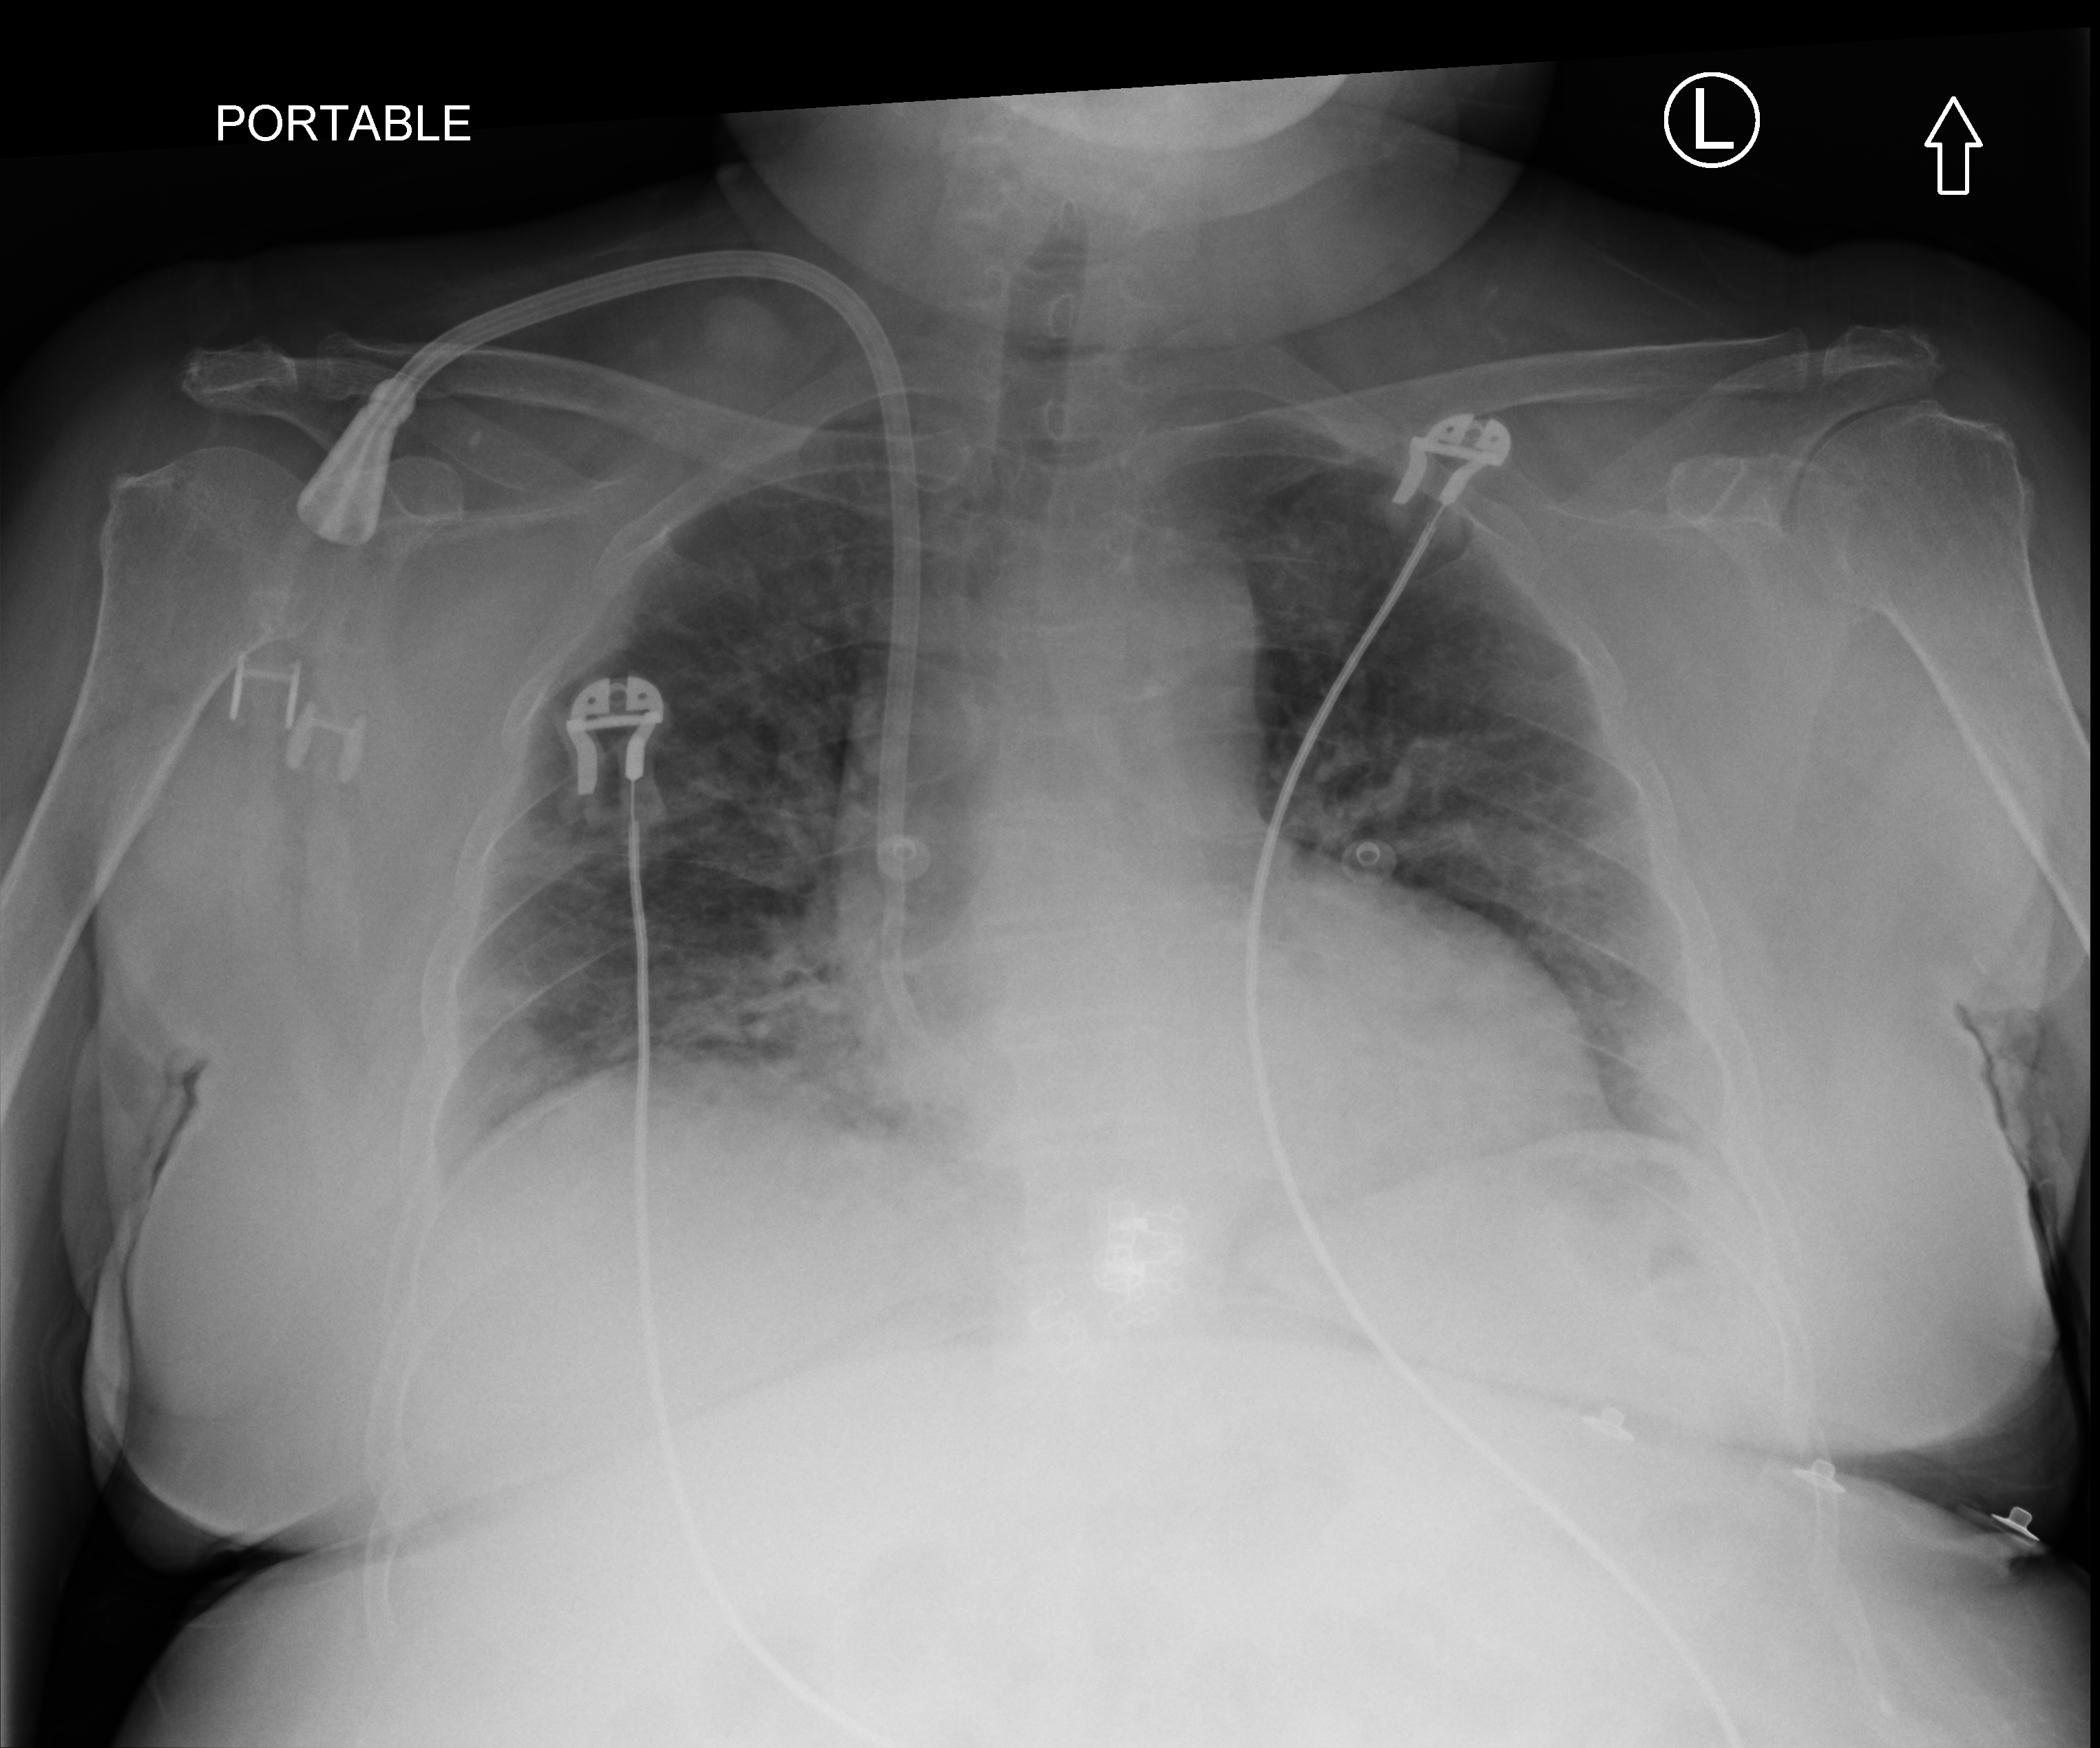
Frontal chest film.
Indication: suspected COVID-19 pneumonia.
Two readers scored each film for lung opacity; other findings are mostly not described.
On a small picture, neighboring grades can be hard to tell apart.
Right lung: ground-glass opacity, involving 25–50%. Left lung: ground-glass opacity, involving 25–50%.